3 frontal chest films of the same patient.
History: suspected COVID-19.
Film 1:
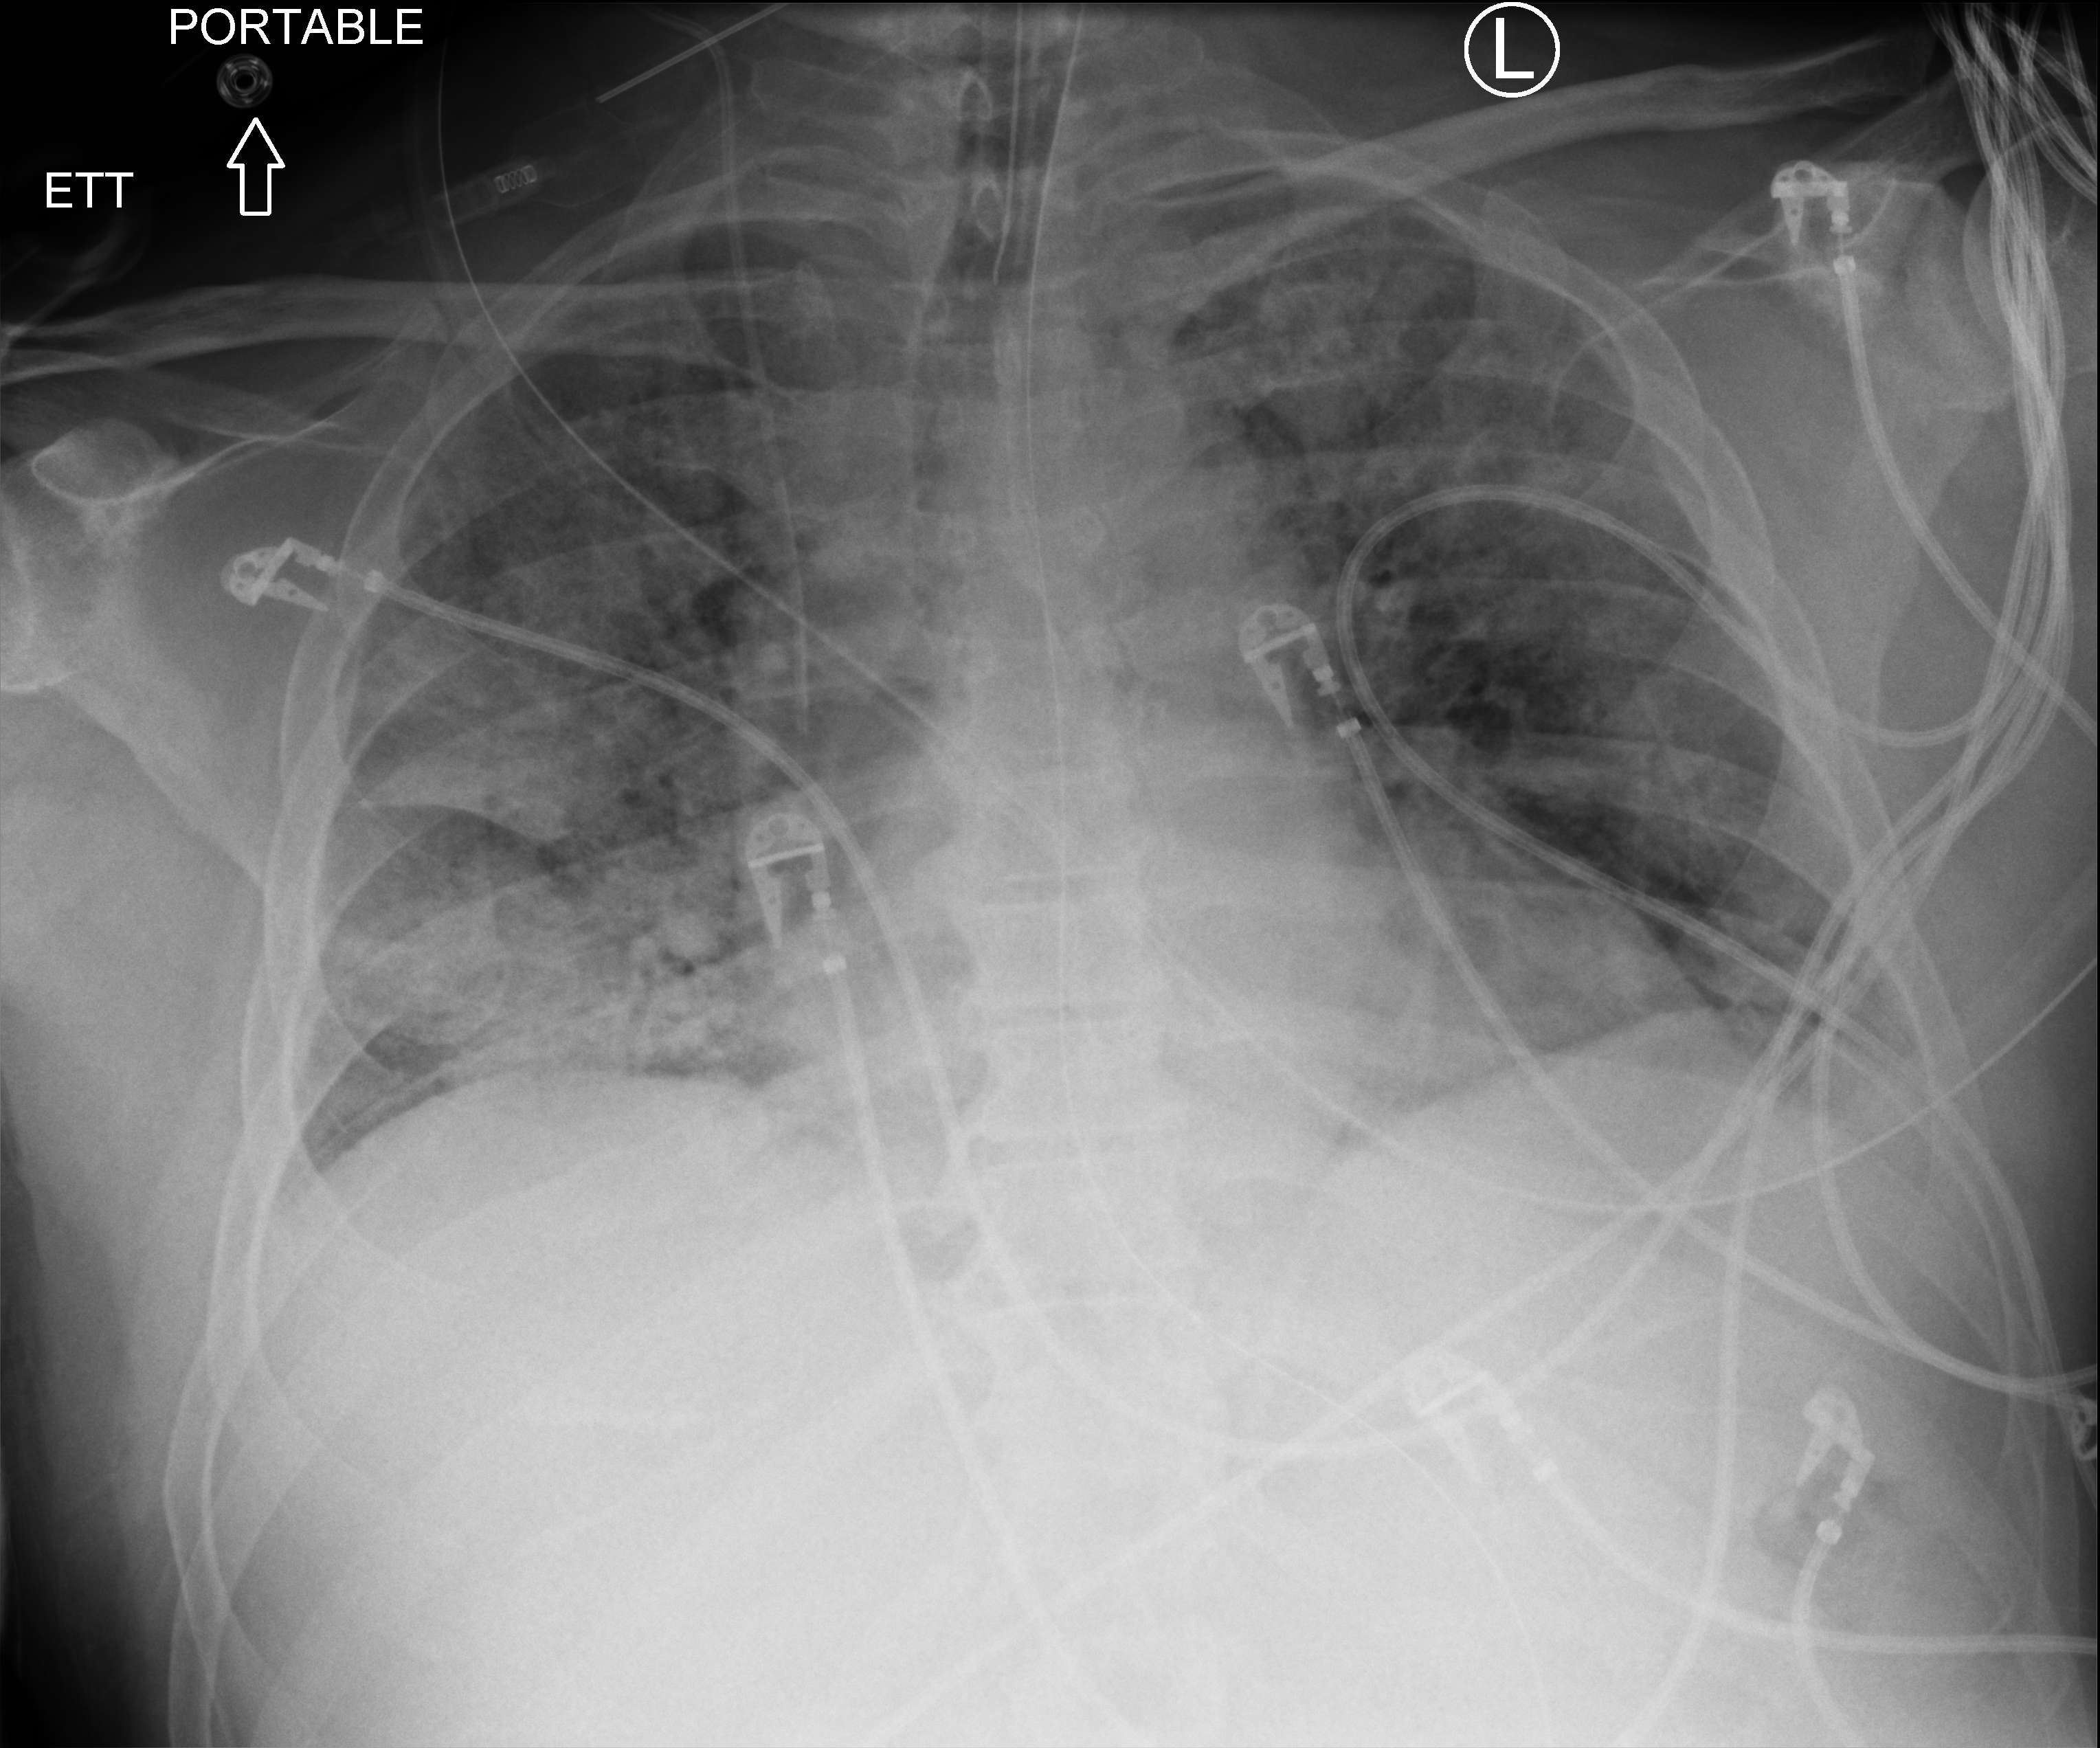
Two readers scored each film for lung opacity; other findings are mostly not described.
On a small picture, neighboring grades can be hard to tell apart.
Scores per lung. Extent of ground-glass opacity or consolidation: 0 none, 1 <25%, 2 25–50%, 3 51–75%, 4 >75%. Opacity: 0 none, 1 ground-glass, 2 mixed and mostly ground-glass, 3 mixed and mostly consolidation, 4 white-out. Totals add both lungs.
Reader 1: extent right 4, left 4 (total 8); opacity right 2, left 2 (total 4).
Reader 2: extent right 4, left 4 (total 8); opacity right 2, left 2 (total 4).
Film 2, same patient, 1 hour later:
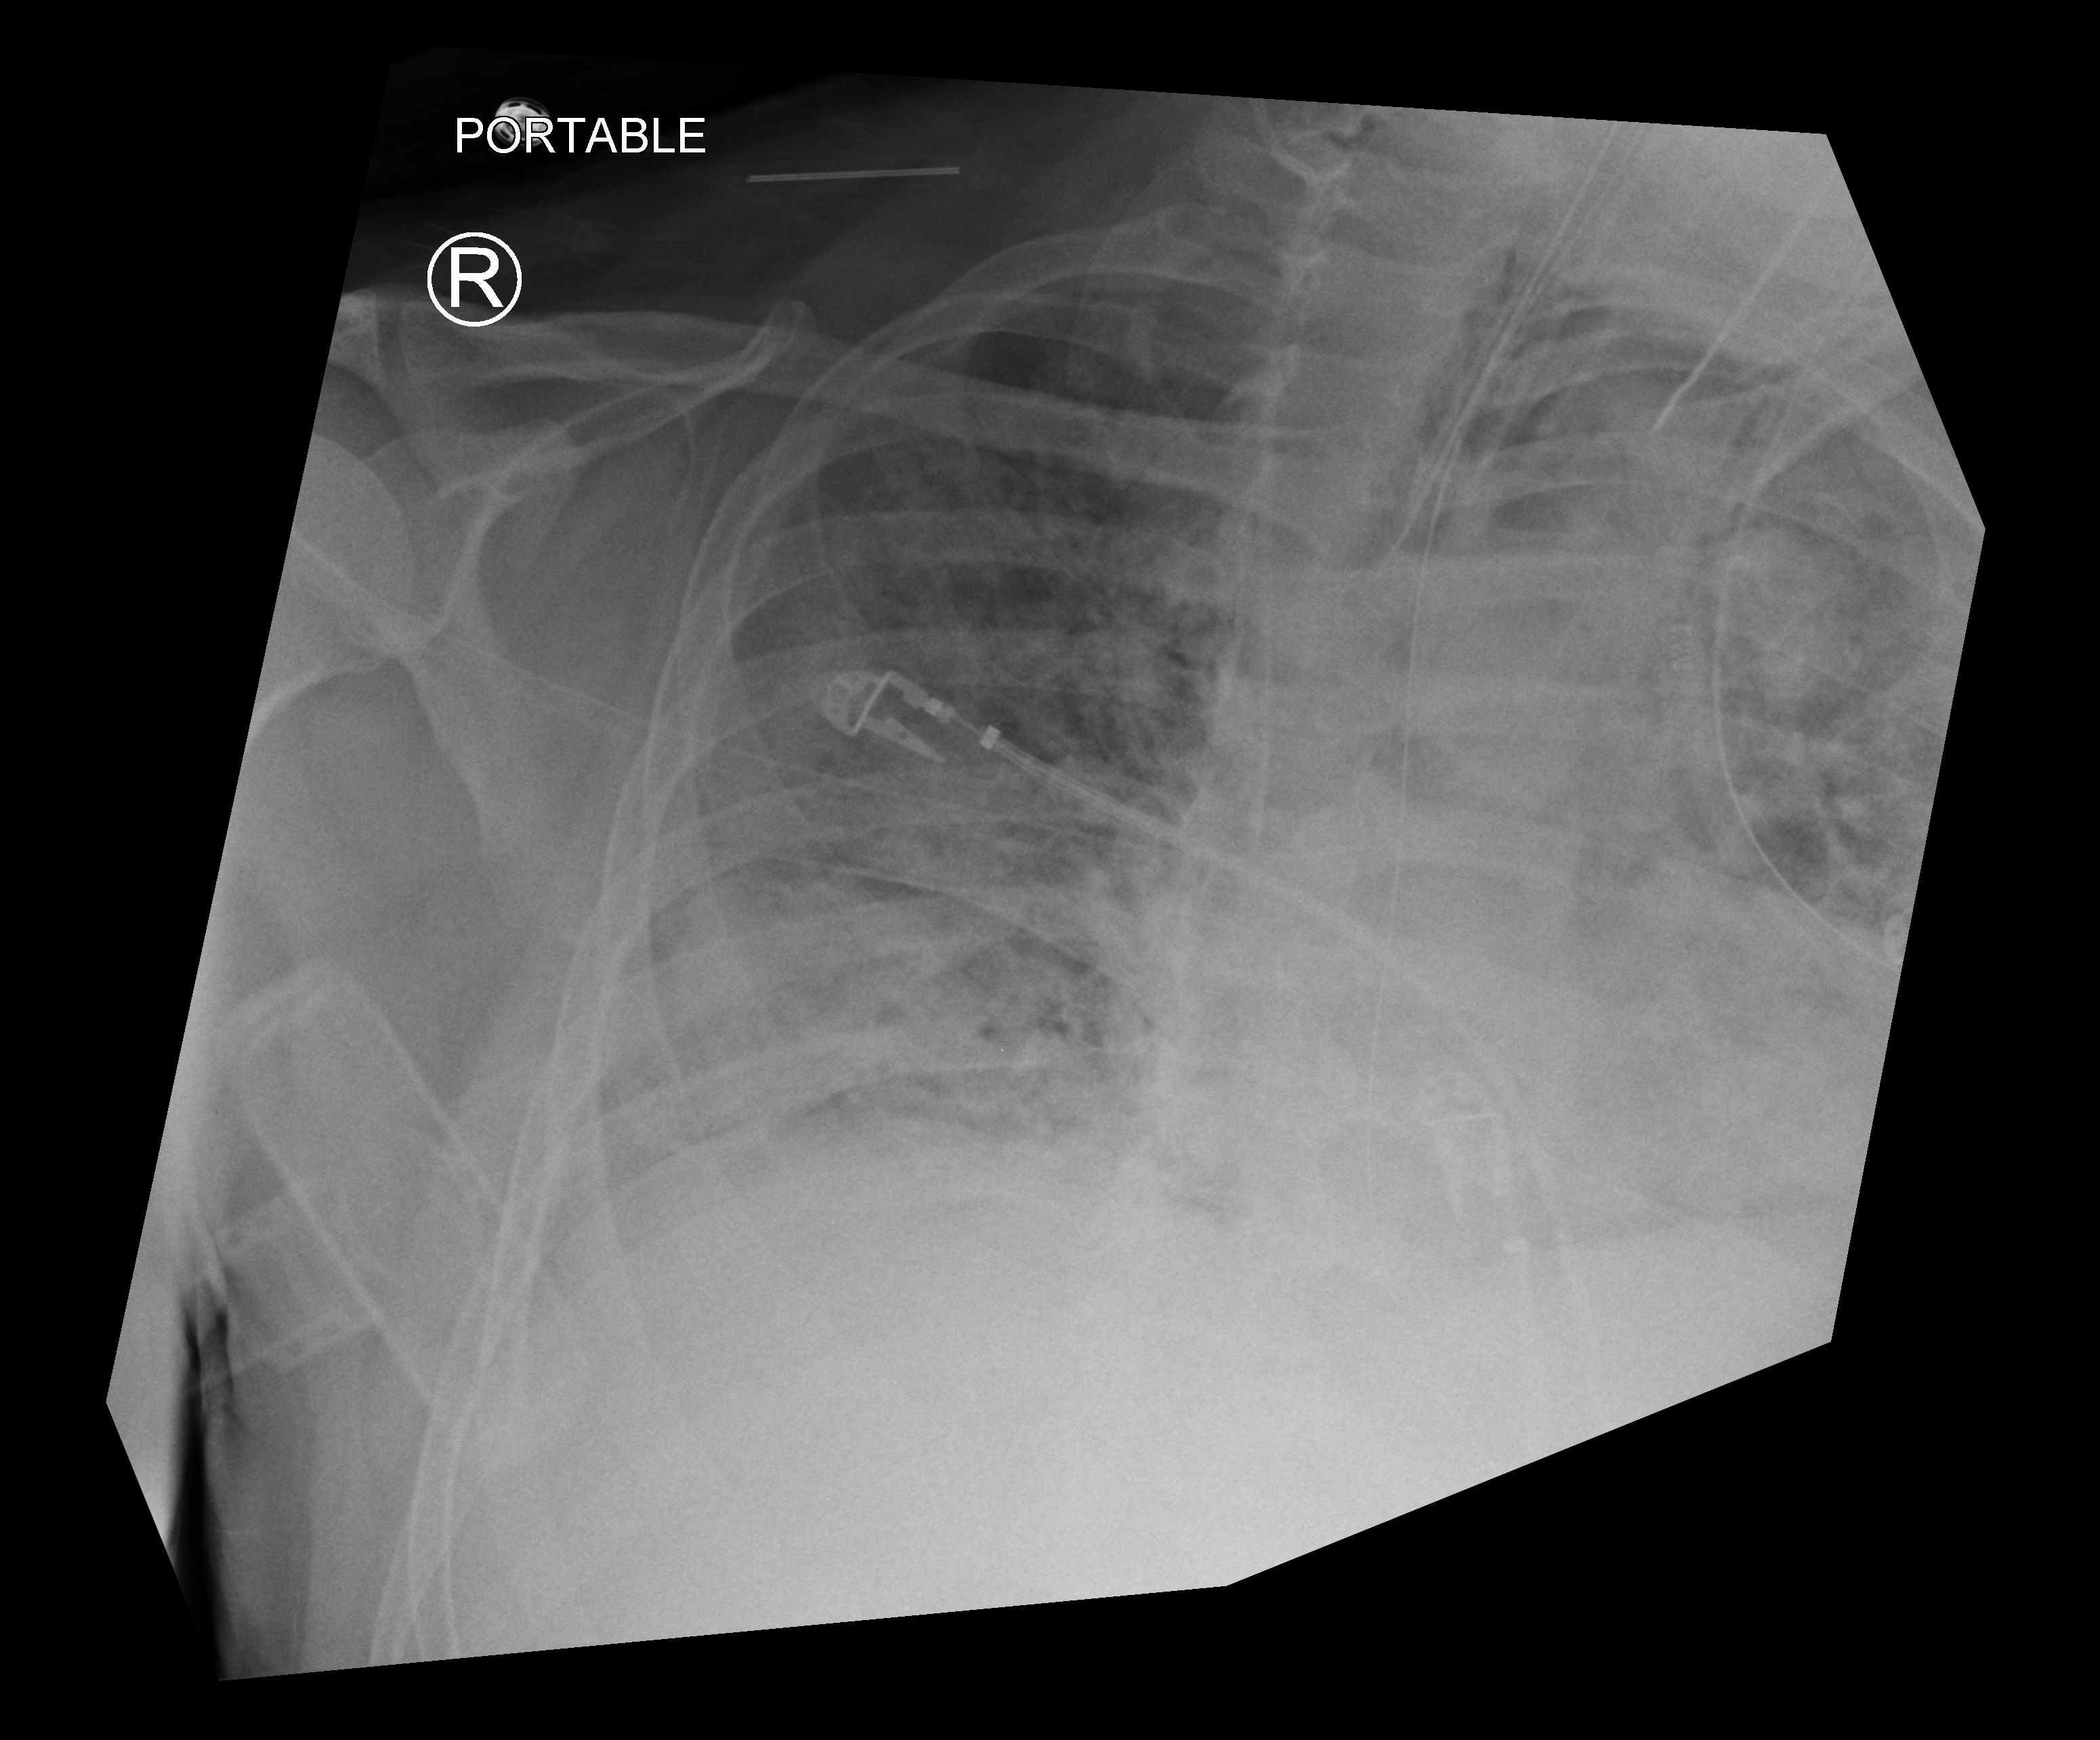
Reader 1: extent right 4, left 4 (total 8); opacity right 3, left 3 (total 6).
Reader 2: extent right 4, left 4 (total 8); opacity right 2, left 2 (total 4).
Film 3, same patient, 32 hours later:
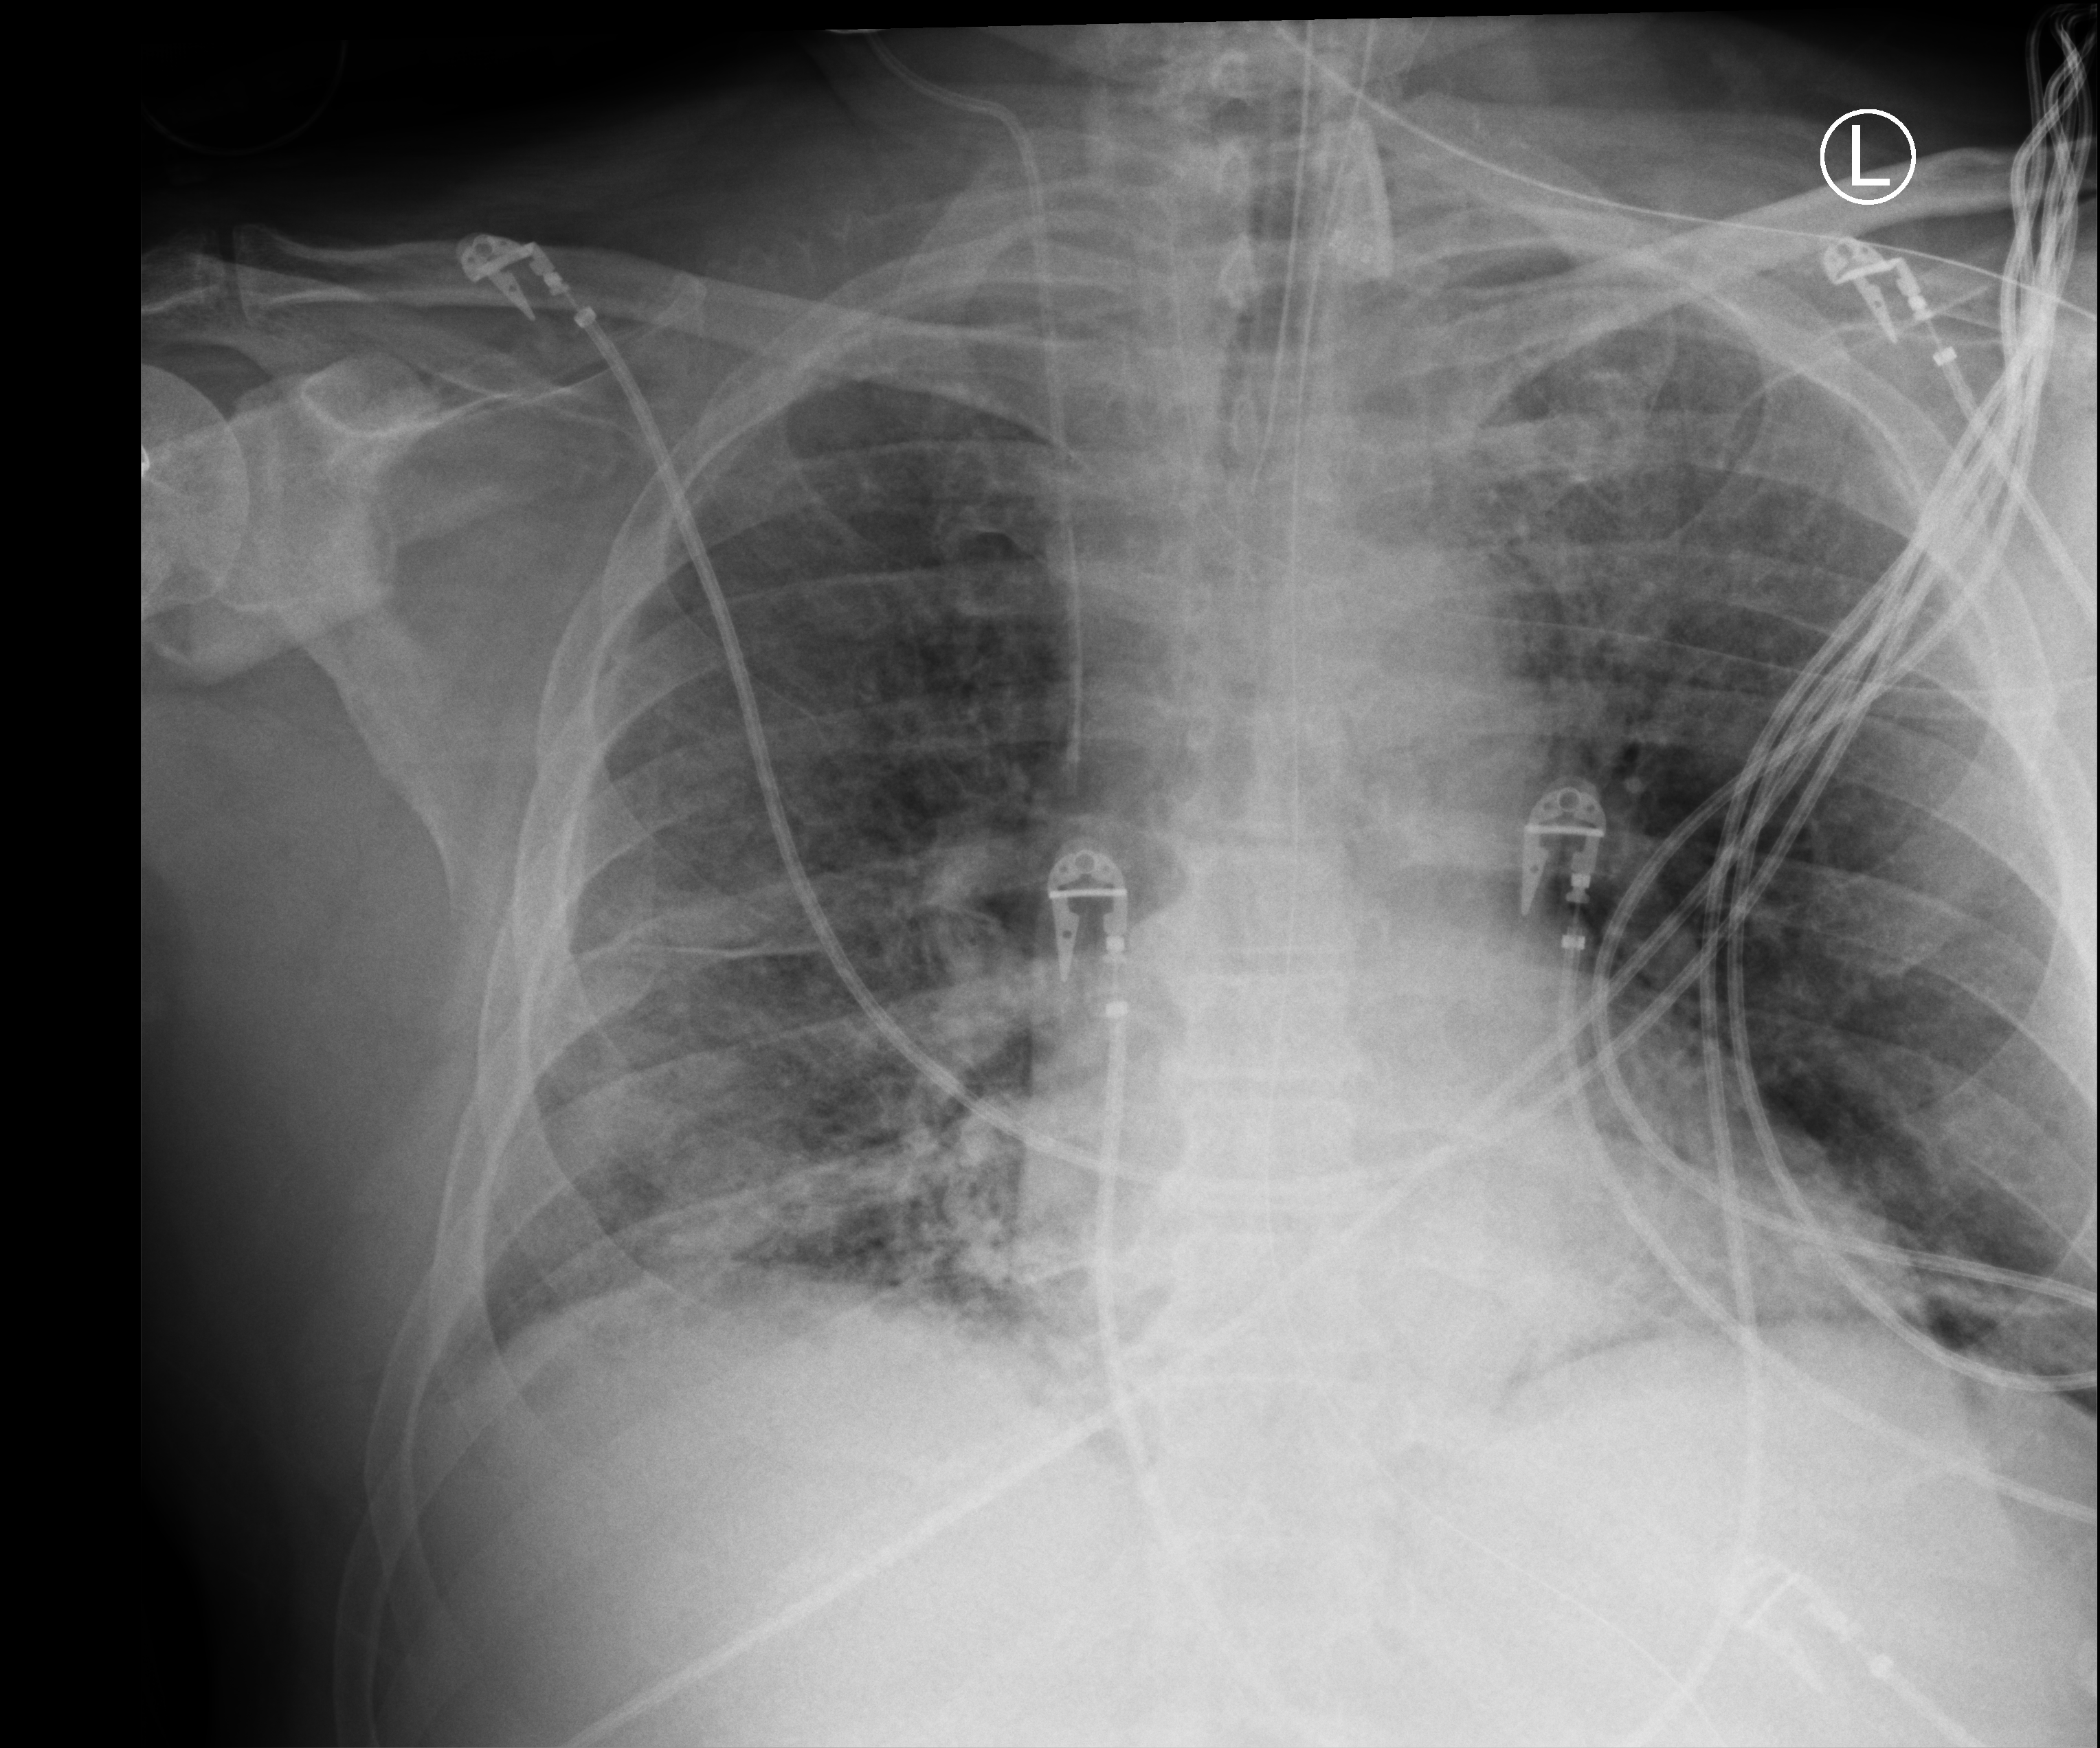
Reader 1: extent right 2, left 1 (total 3); opacity right 1, left 2 (total 3).
Reader 2: extent right 2, left 2 (total 4); opacity right 2, left 2 (total 4).
From the first film to the last, mean total extent fell from 8 to 3.5 of 8.